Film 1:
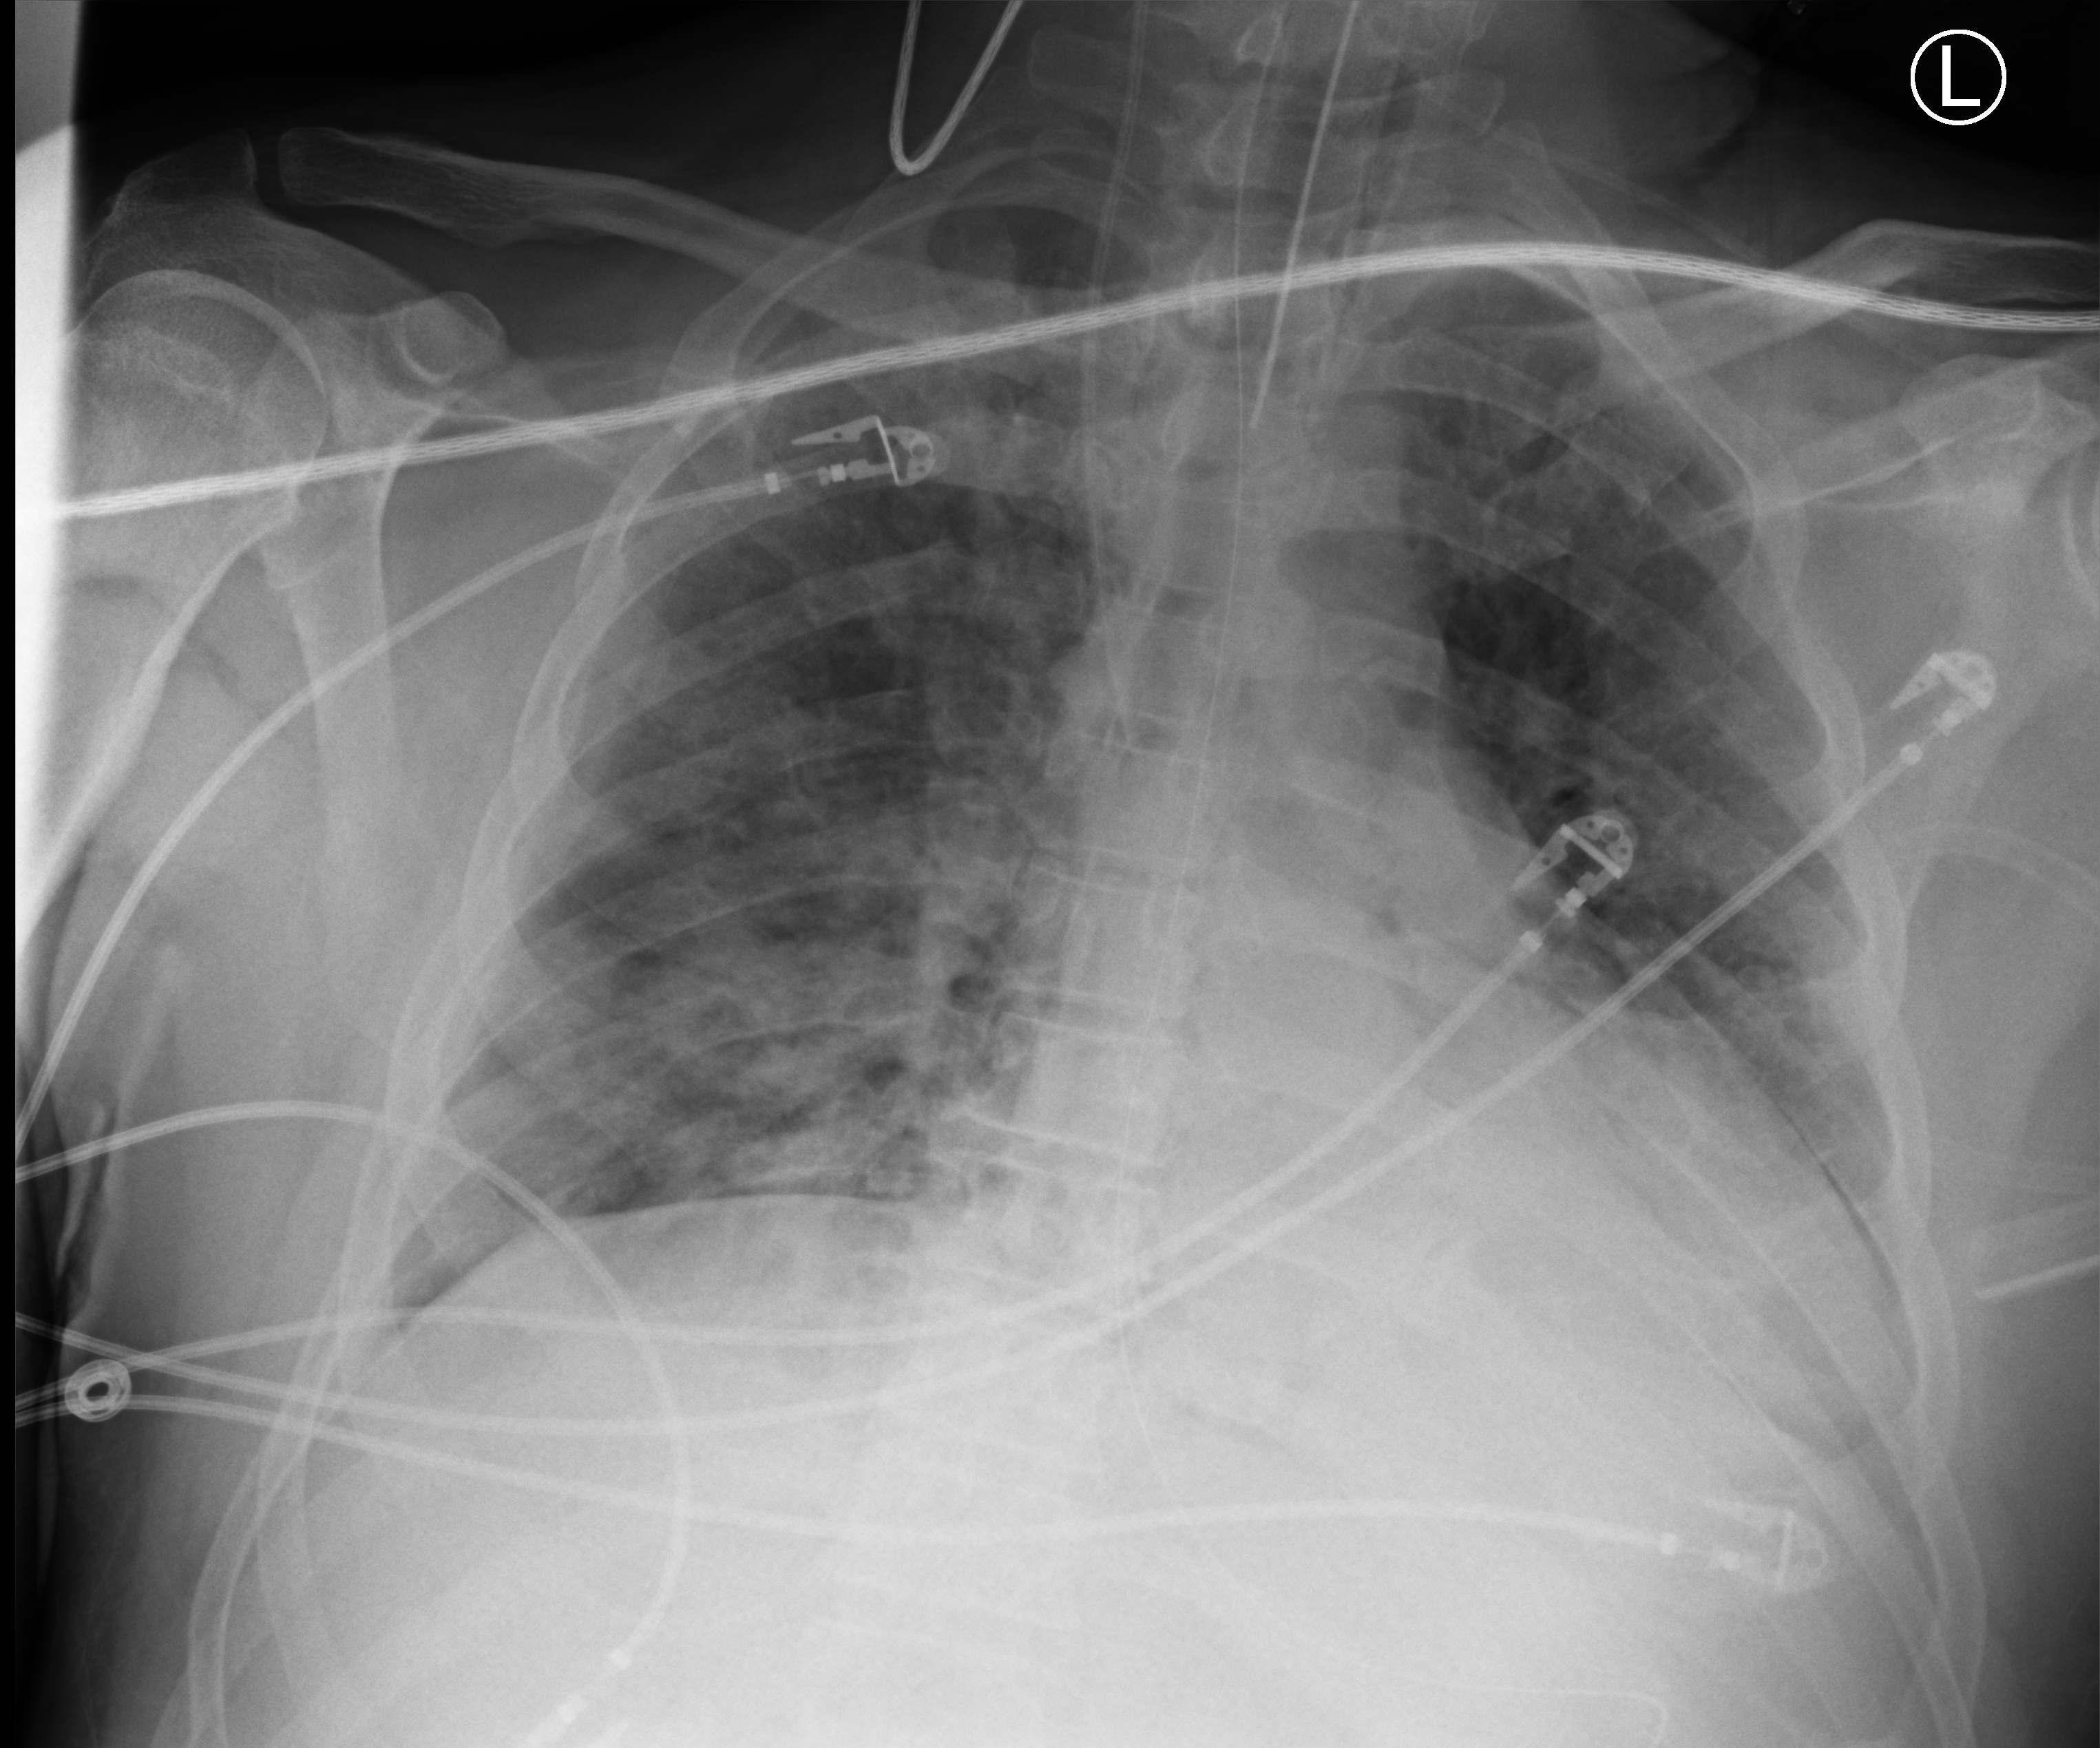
Frontal chest film.
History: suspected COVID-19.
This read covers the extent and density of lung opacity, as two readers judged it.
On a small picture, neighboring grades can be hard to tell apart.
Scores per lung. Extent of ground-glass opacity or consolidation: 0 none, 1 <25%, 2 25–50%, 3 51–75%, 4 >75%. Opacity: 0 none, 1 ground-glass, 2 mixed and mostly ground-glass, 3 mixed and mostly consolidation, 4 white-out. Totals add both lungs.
Reader 1: extent right 2, left 2 (total 4); opacity right 1, left 1 (total 2).
Reader 2: extent right 4, left 2 (total 6); opacity right 2, left 2 (total 4).
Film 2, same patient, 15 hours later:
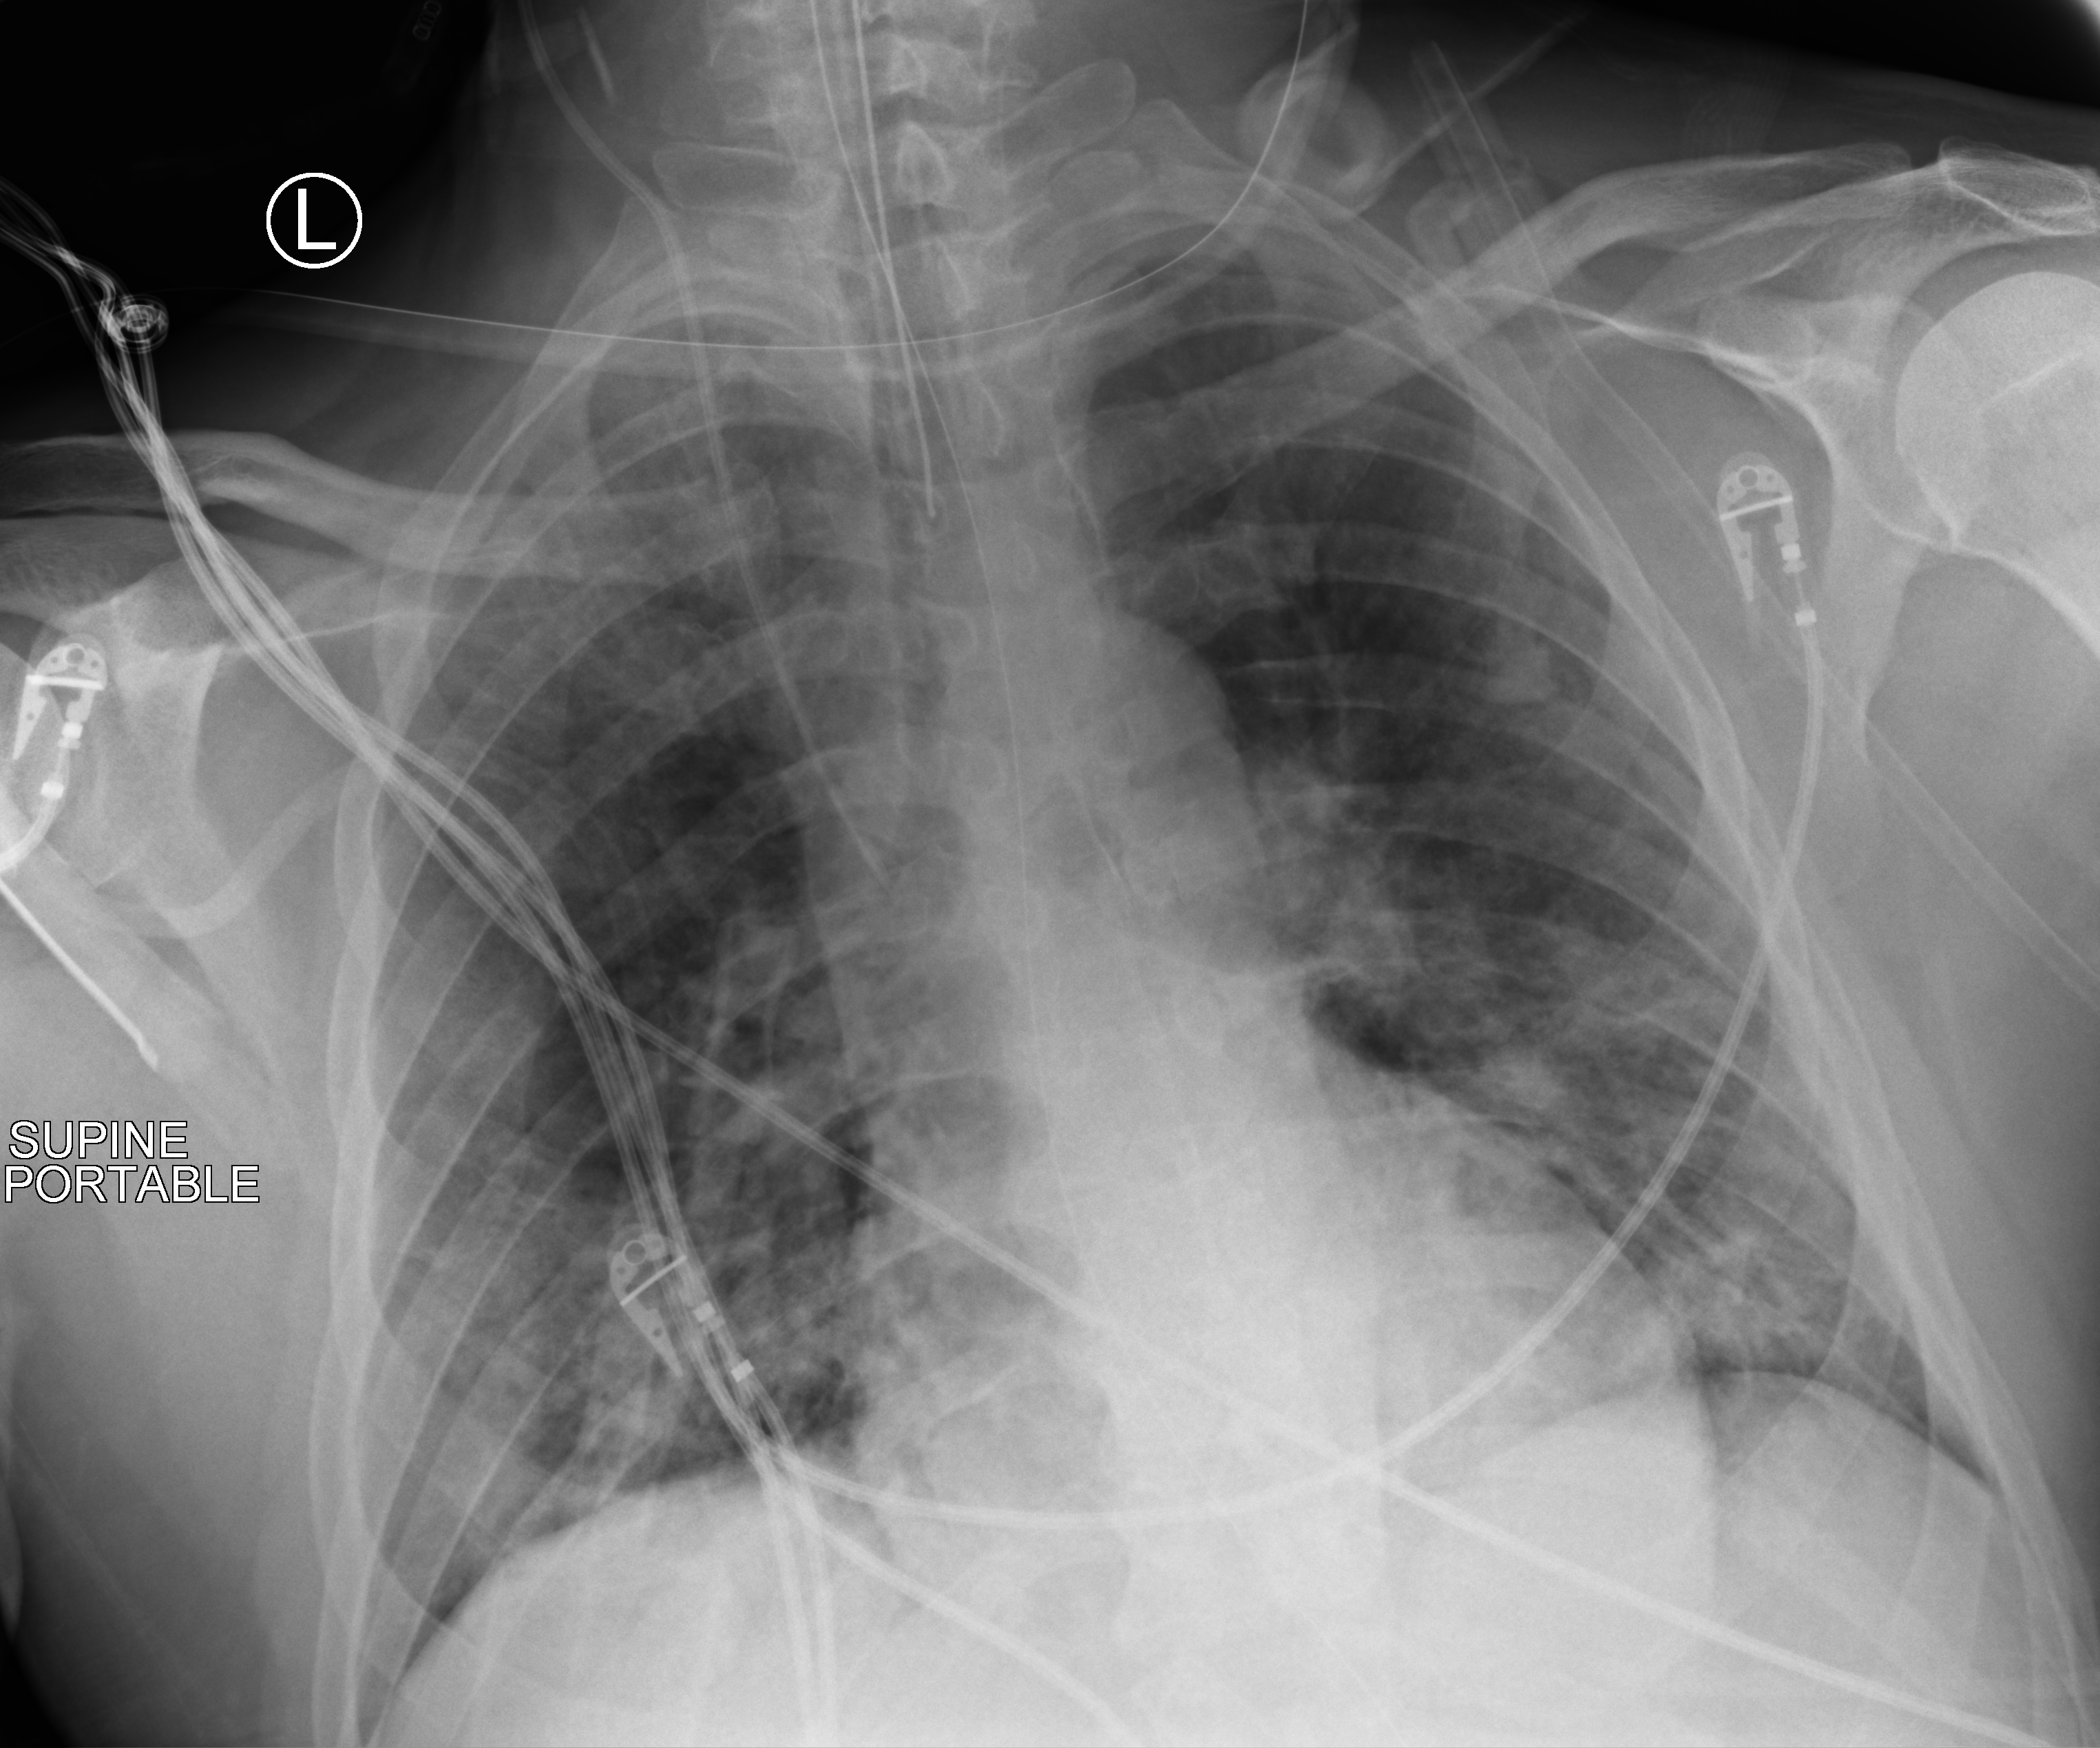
Reader 1: extent right 2, left 2 (total 4); opacity right 1, left 2 (total 3).
Reader 2: extent right 2, left 2 (total 4); opacity right 1, left 2 (total 3).
Mean total extent fell from 5 of 8 on the first film to 4 on the last.